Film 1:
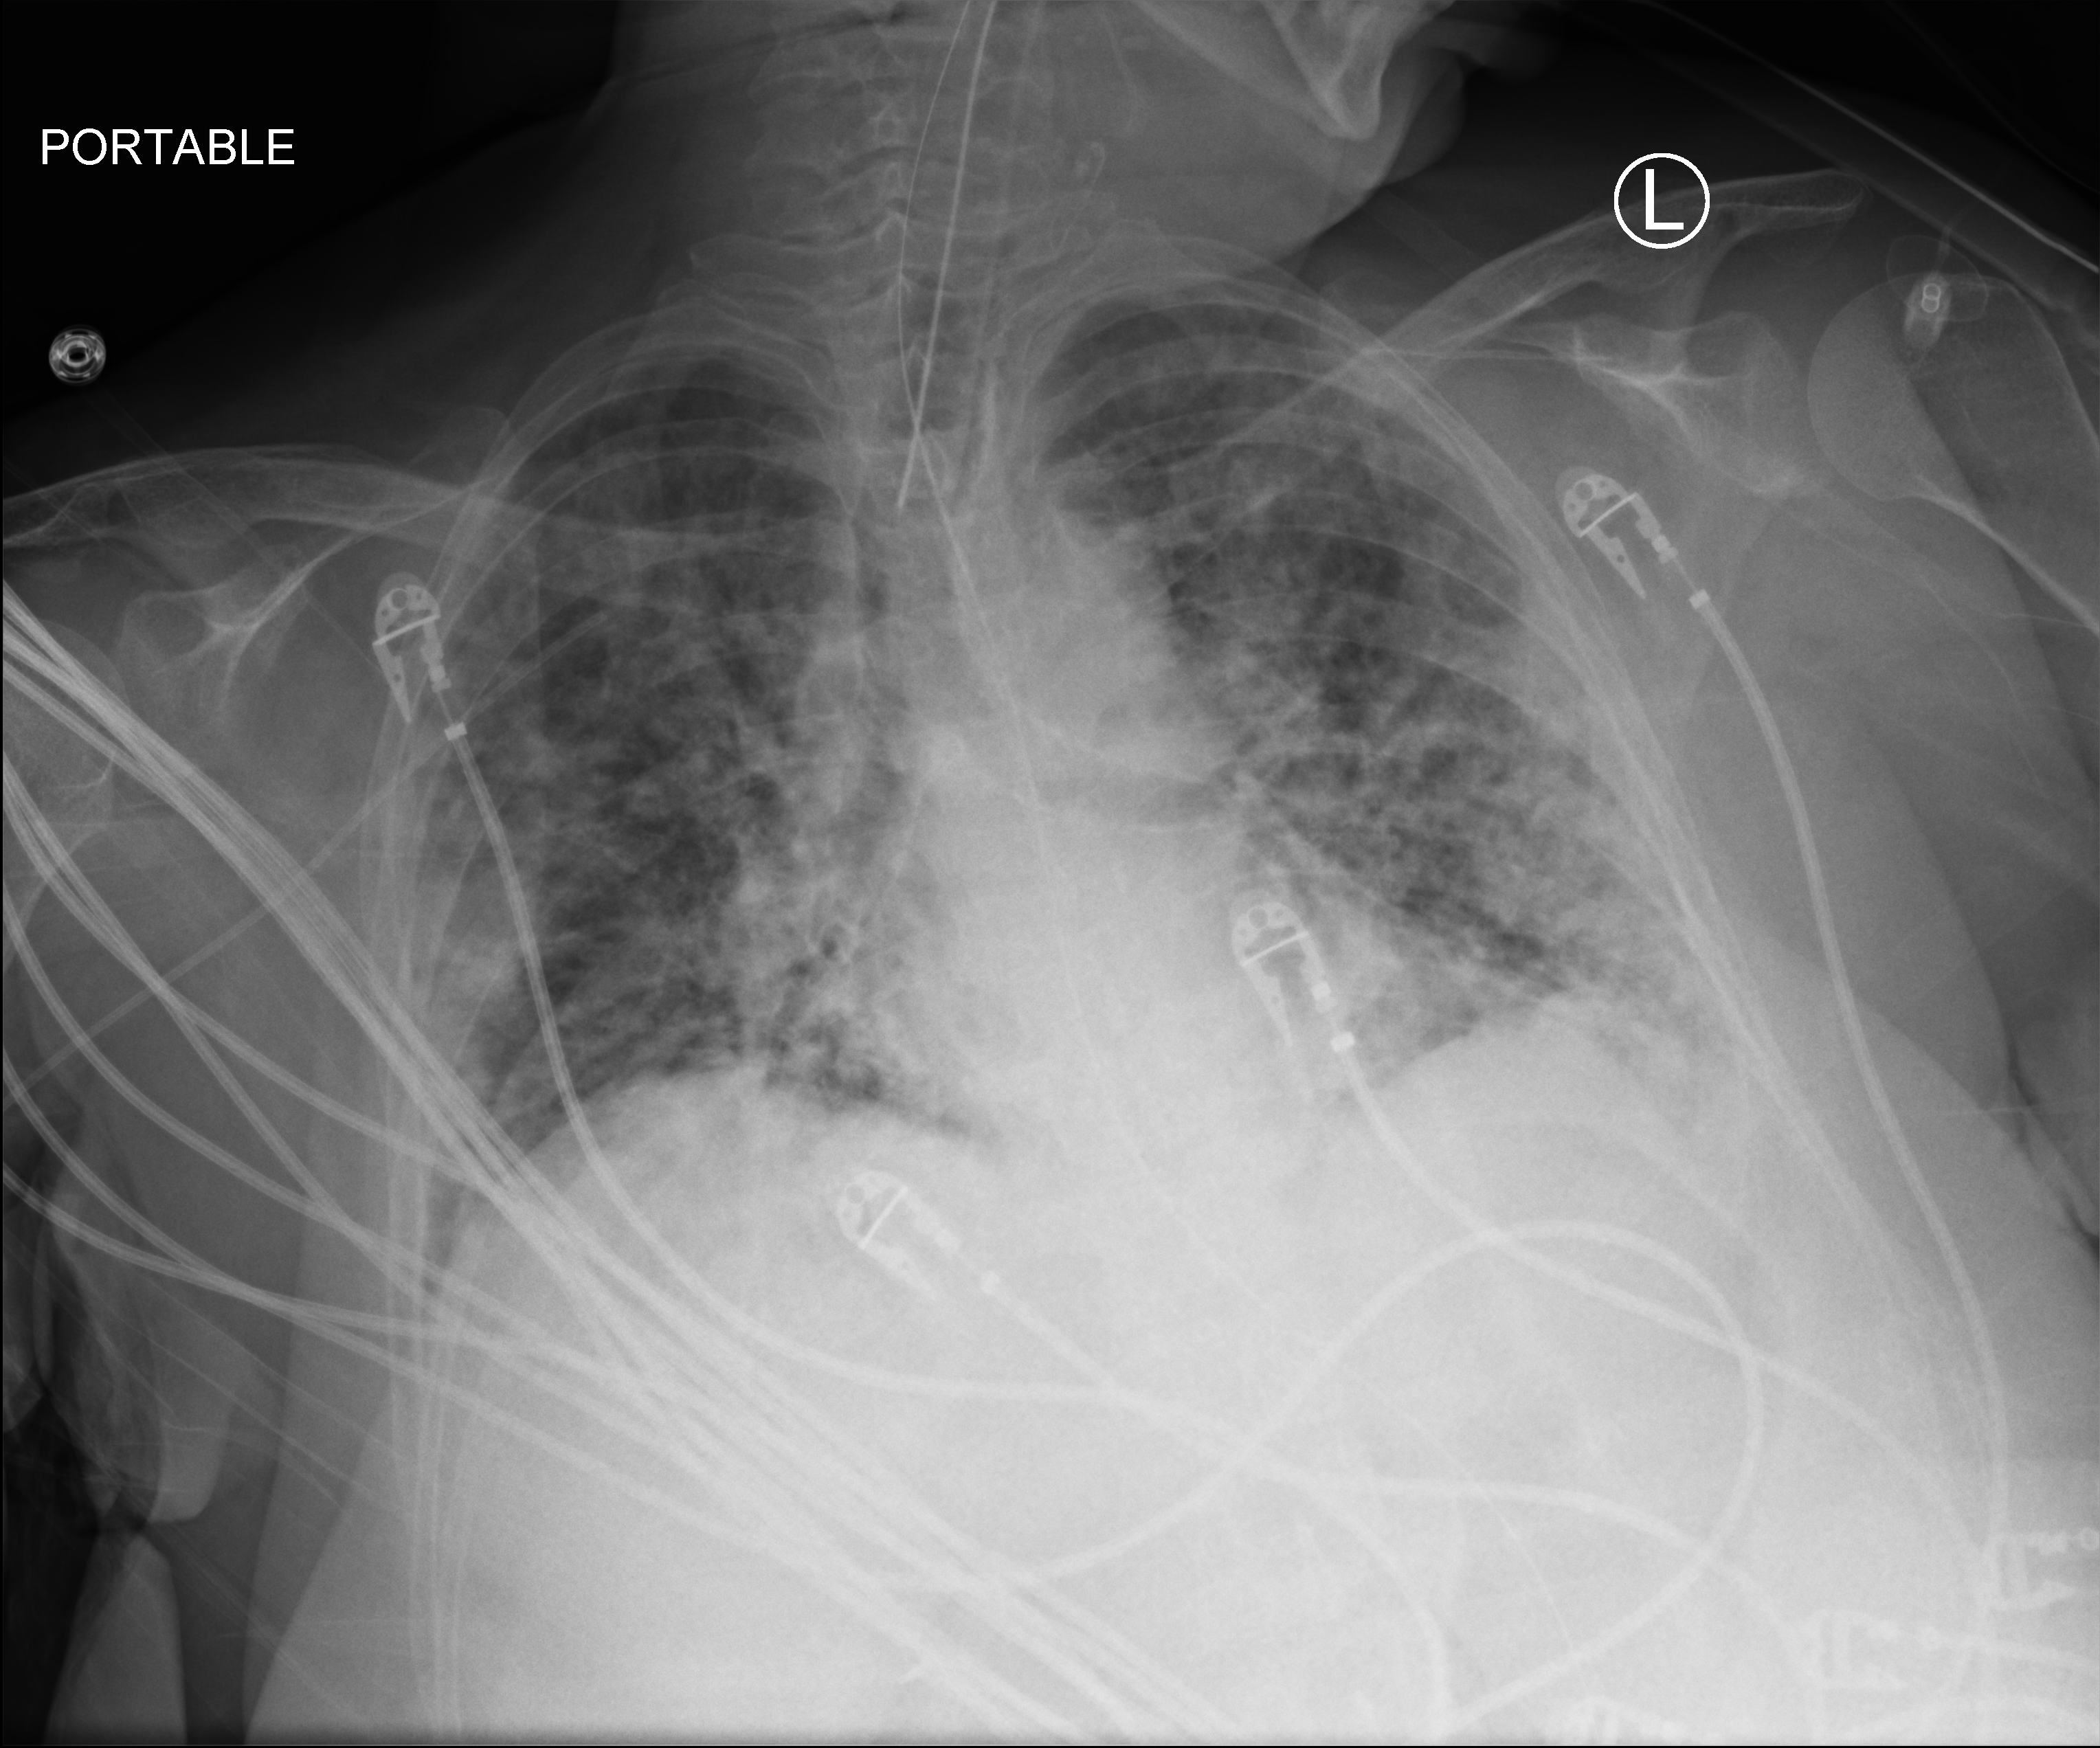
Chest X-ray, frontal view.
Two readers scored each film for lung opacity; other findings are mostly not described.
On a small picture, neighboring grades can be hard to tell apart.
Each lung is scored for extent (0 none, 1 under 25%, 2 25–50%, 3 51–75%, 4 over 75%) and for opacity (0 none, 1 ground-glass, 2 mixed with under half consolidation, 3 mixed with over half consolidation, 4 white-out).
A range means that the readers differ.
Right lung extent 3–4, opacity 2–3; left lung extent 3–4, opacity 3. Mean totals: extent 7 of 8, opacity 5.5 of 8.
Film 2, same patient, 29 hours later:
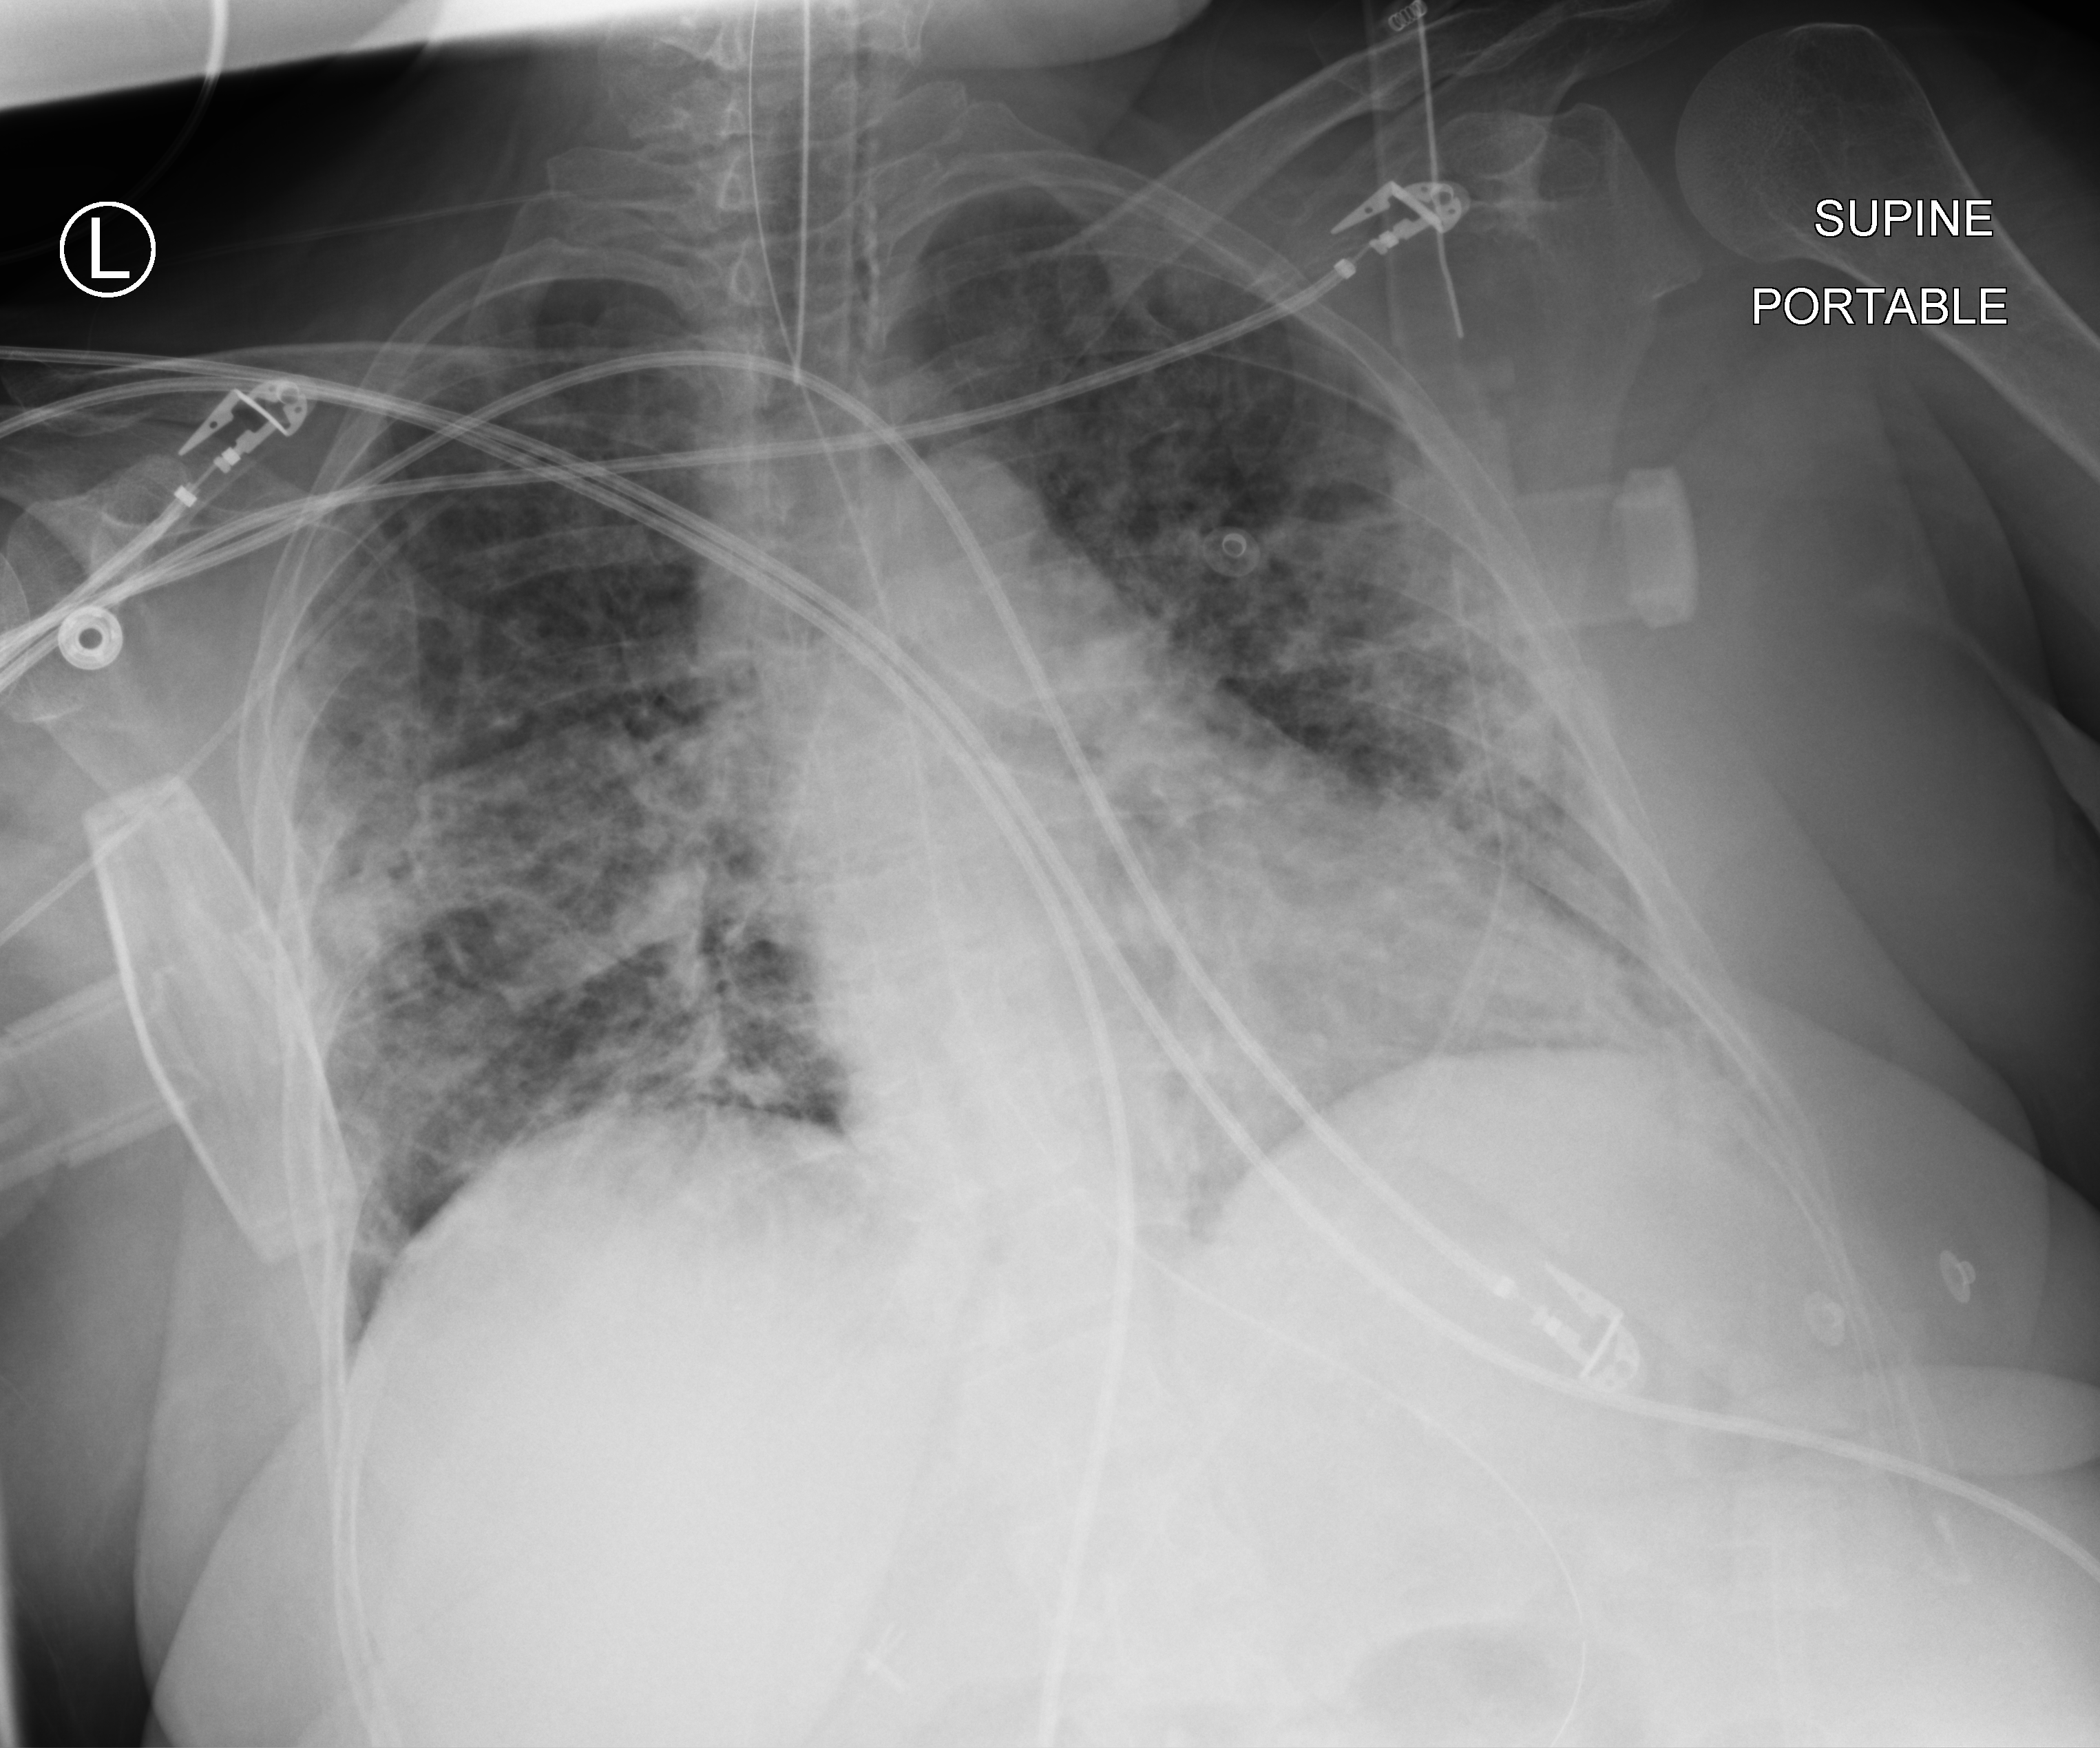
Right lung extent 3–4, opacity 2–3; left lung extent 3–4, opacity 2–3. Mean totals: extent 7 of 8, opacity 5 of 8.
The first and last films have the same mean total extent, 7 of 8.